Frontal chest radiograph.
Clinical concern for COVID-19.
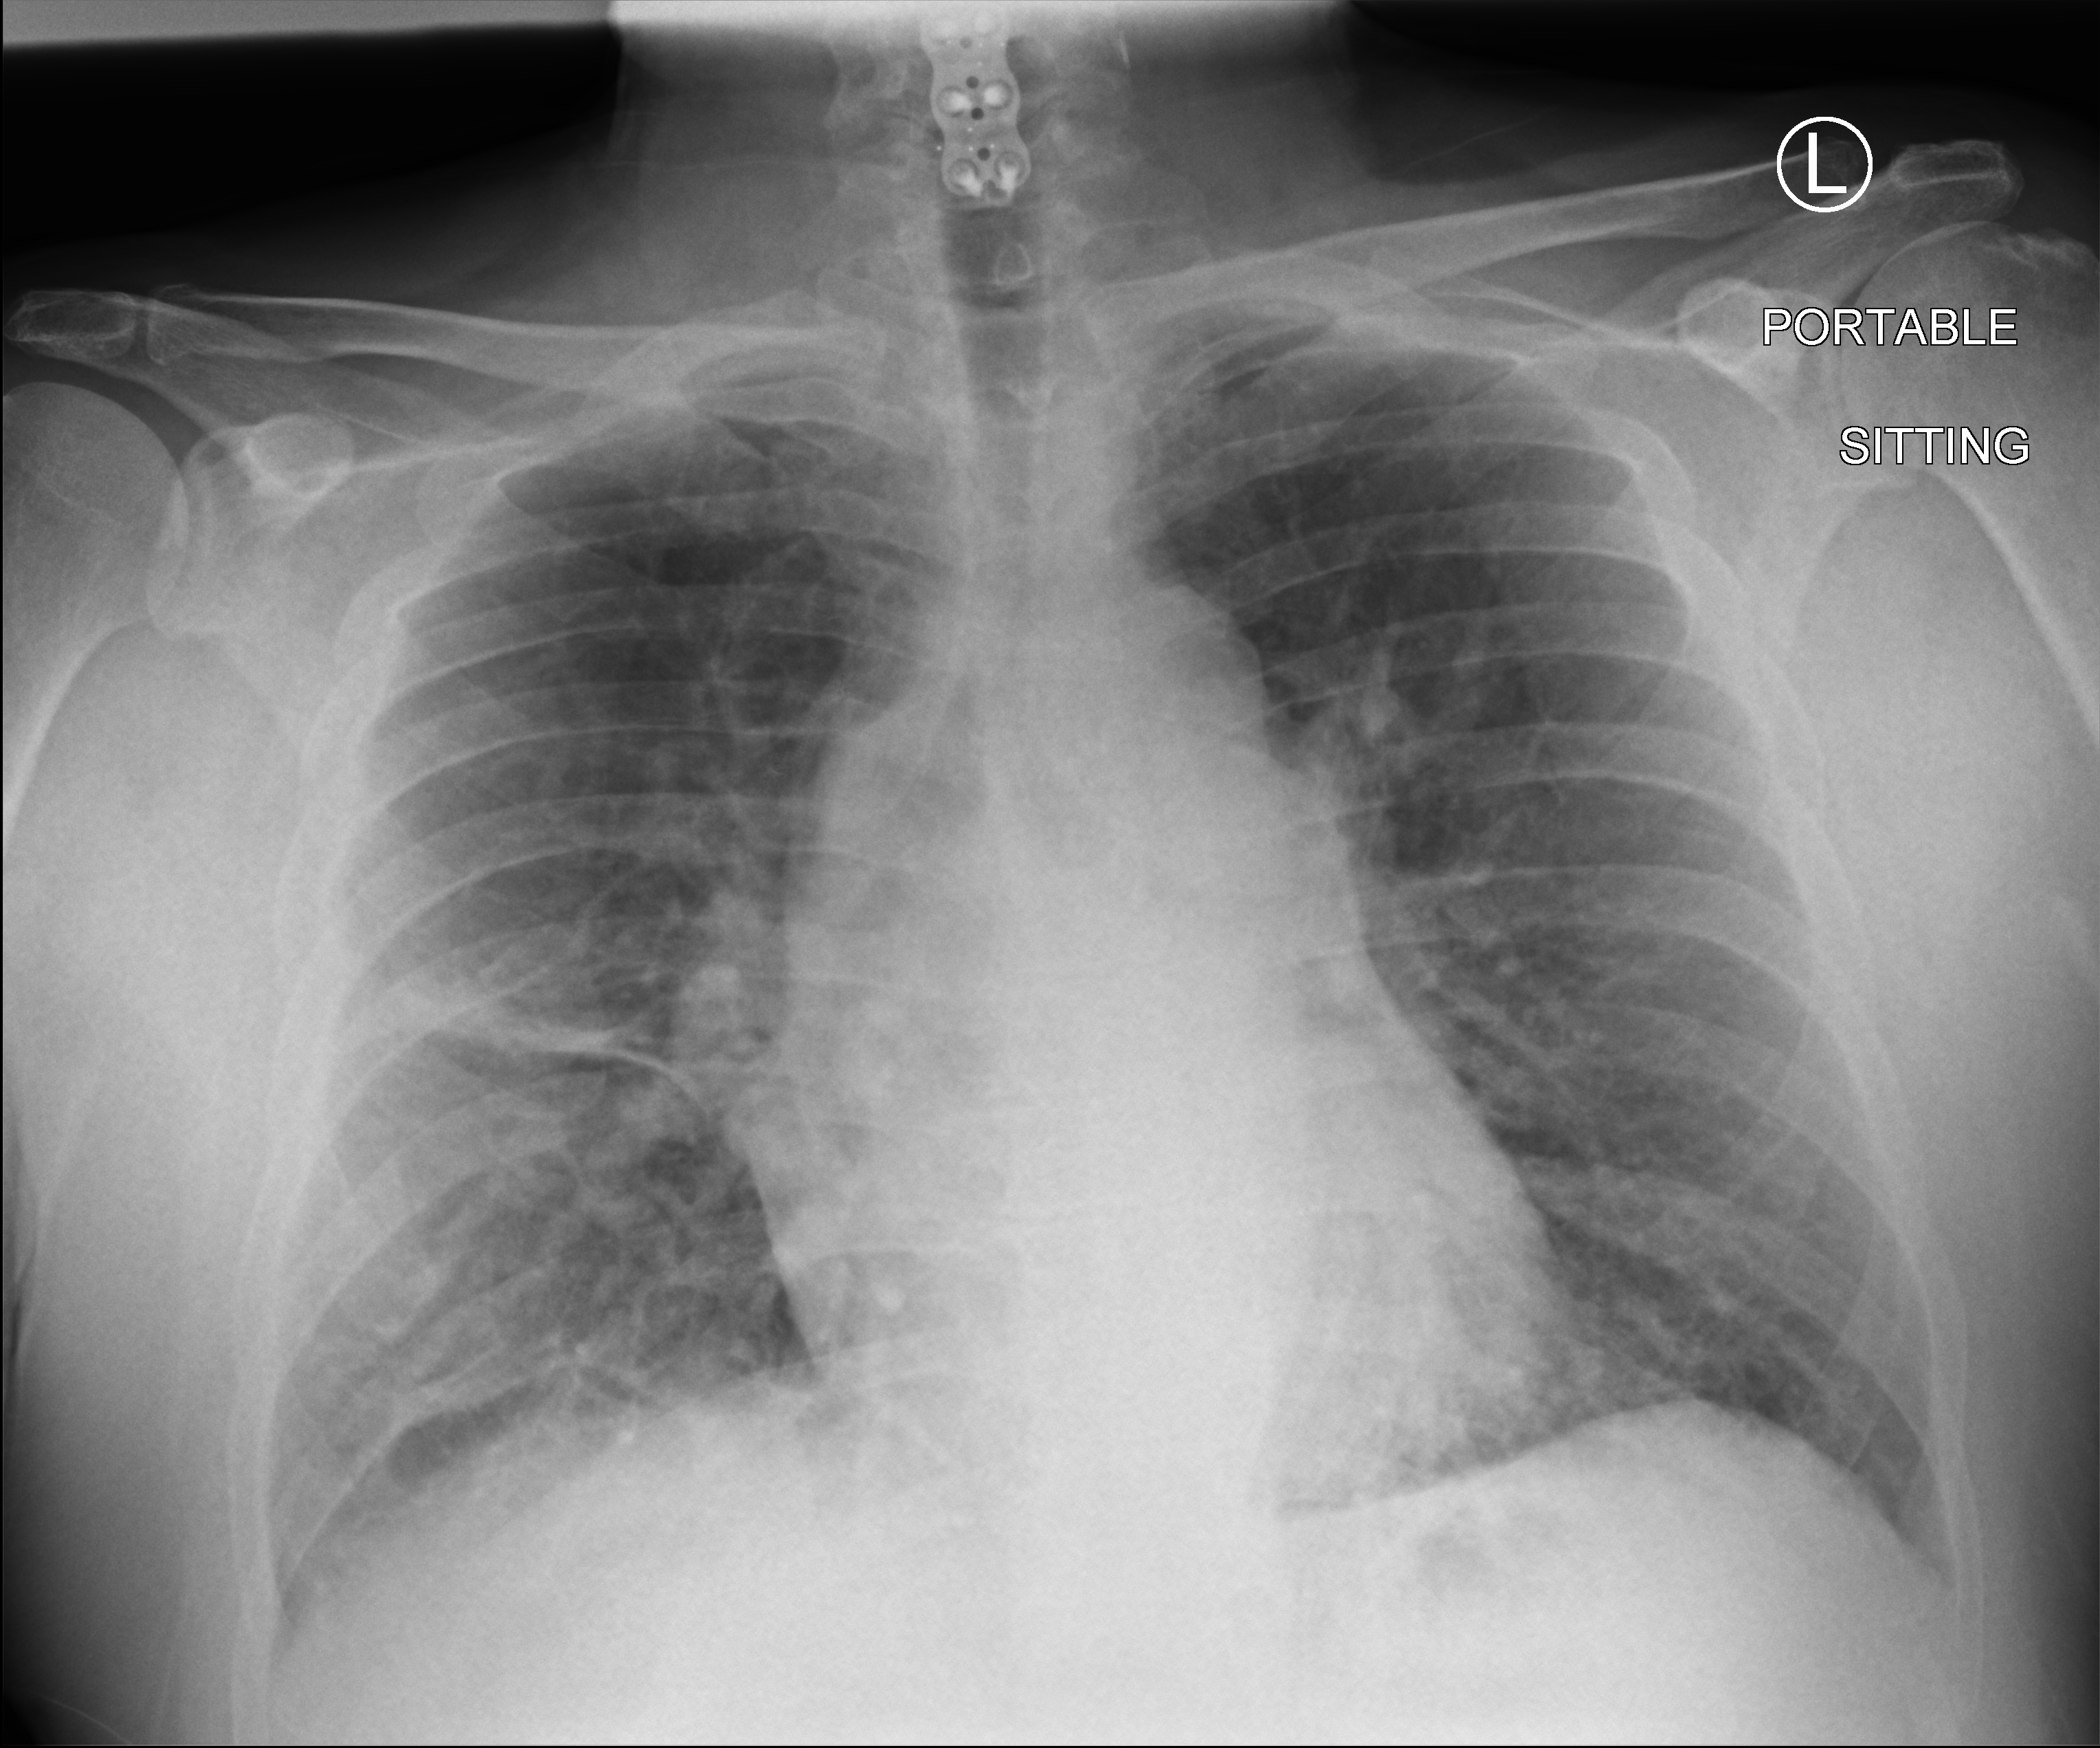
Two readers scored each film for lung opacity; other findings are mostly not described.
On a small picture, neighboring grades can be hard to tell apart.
Right lung: one reader saw ground-glass opacity, involving 25–50%; the other saw mixed opacity, mostly ground-glass, involving 25–50%. Left lung: clear to one reader; ground-glass opacity involving under 25% to the other.